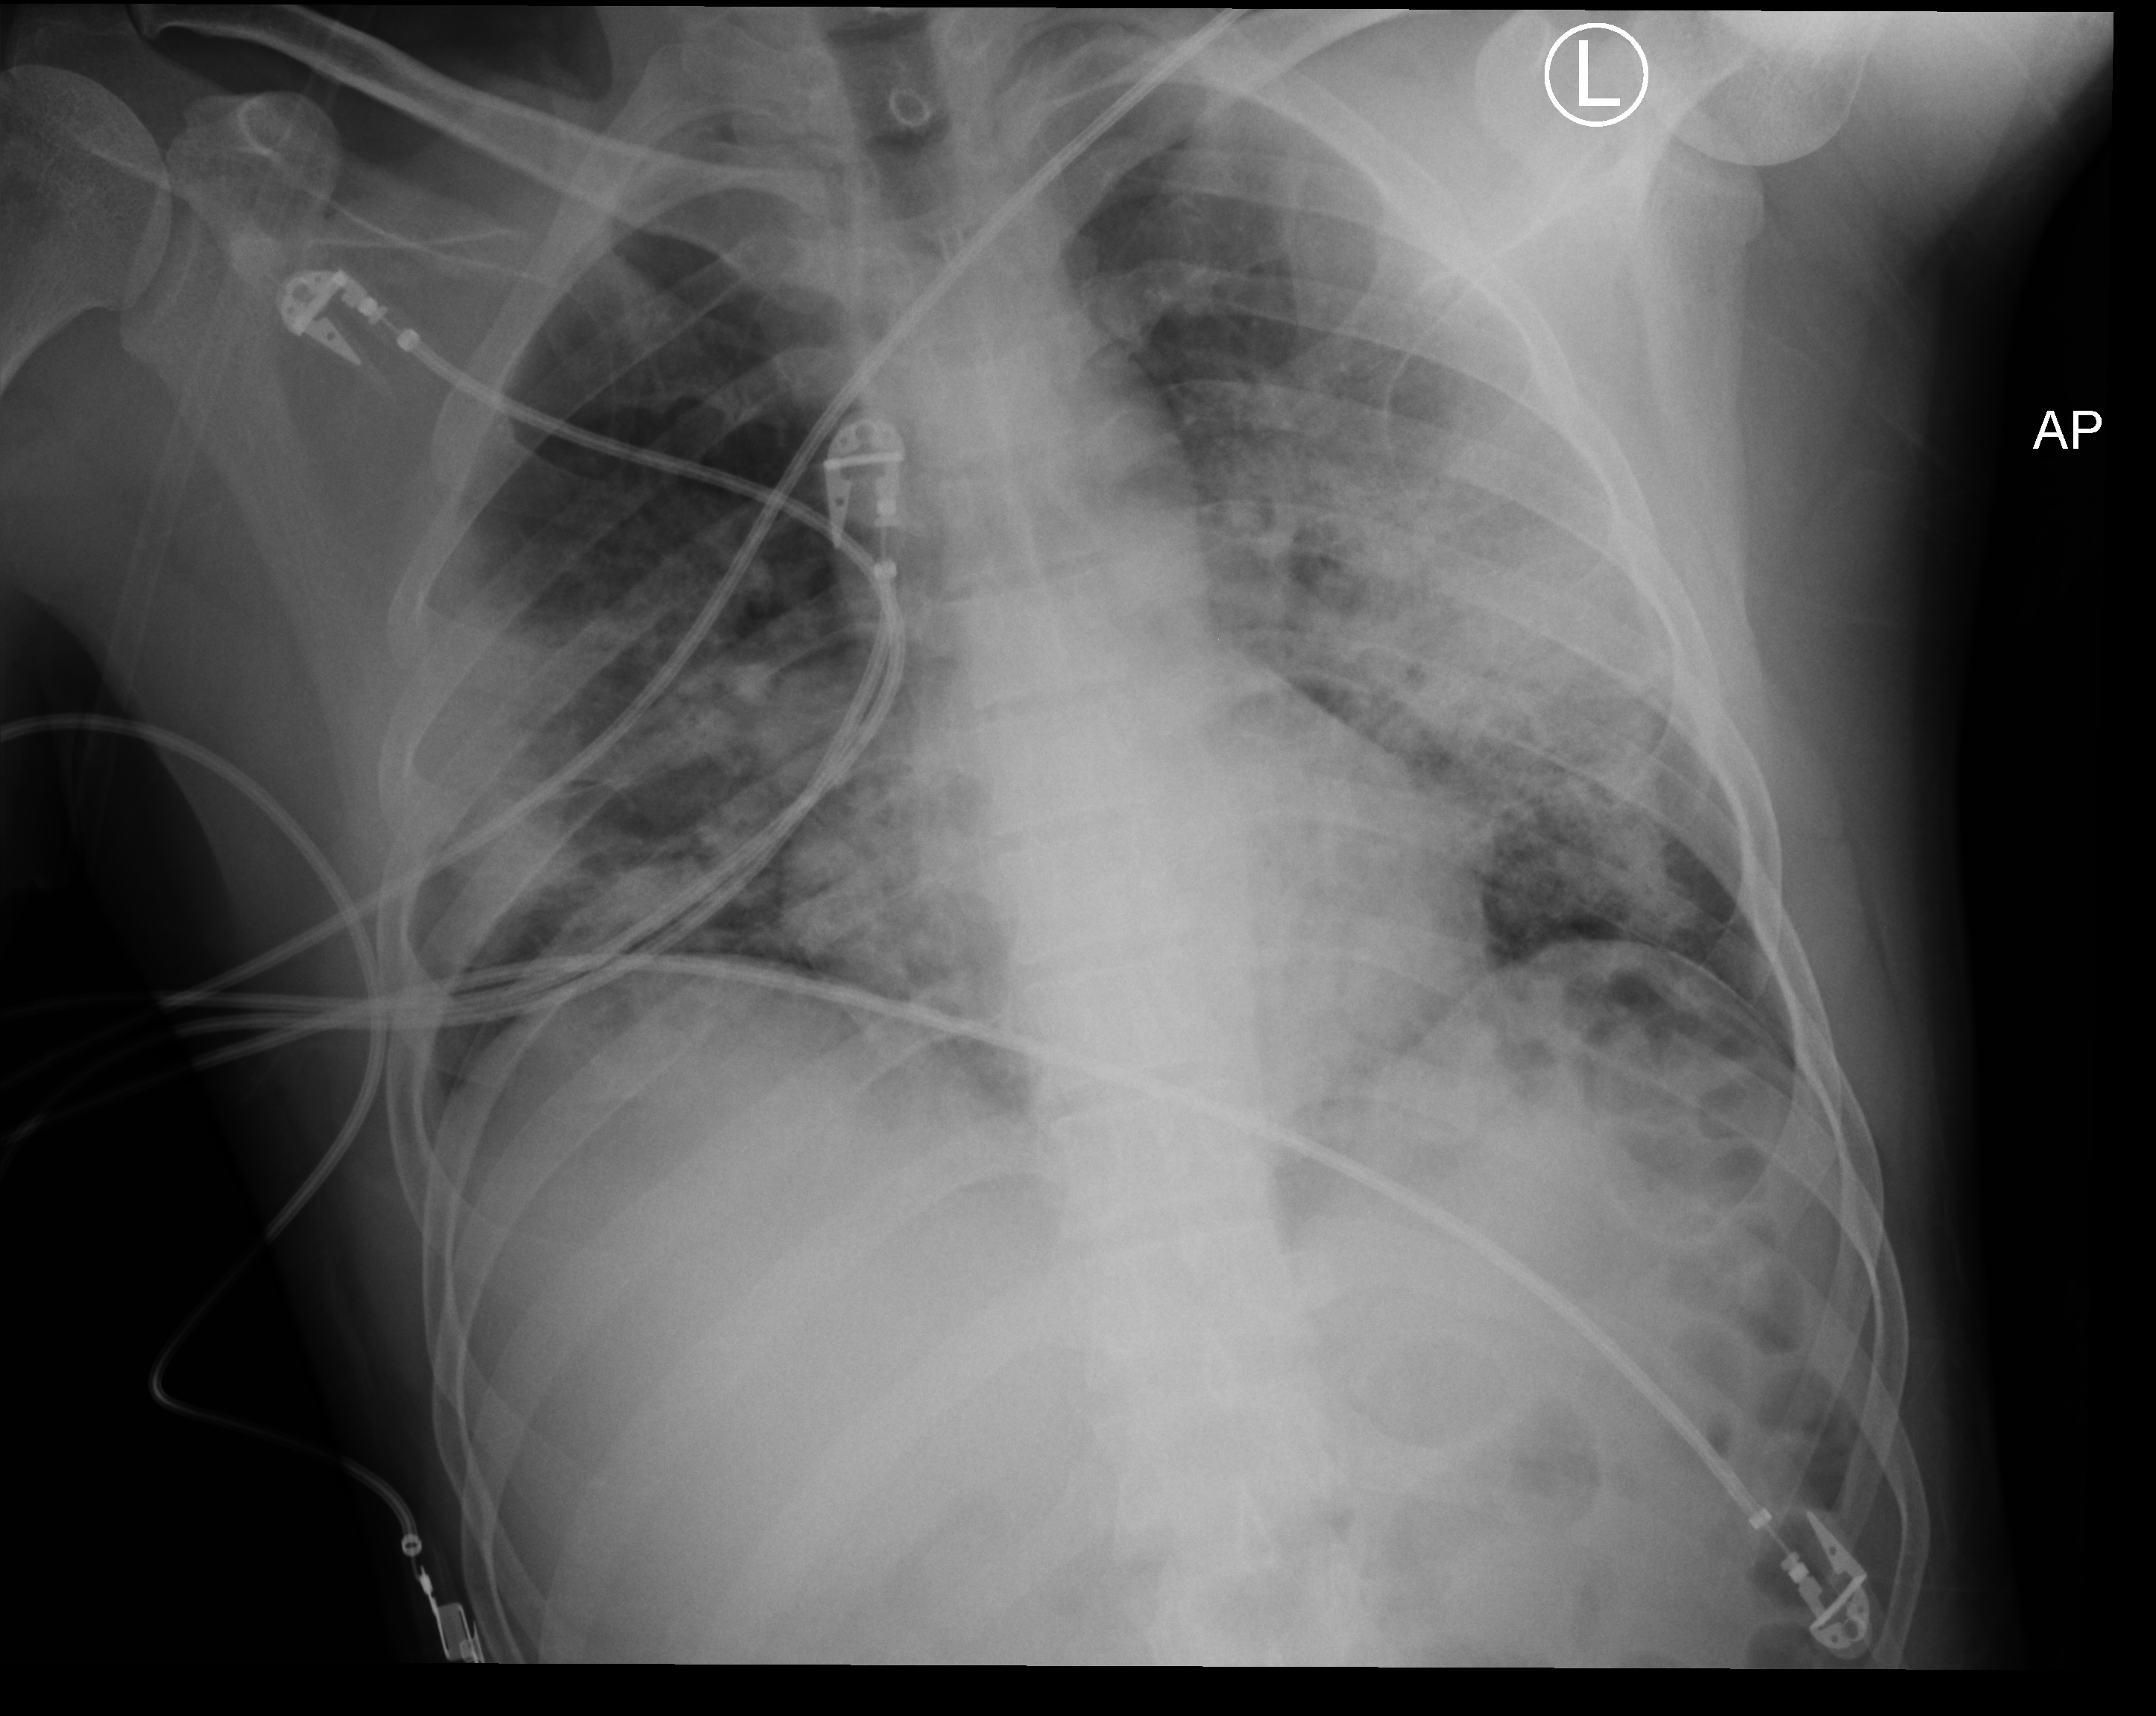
Chest X-ray, frontal view.
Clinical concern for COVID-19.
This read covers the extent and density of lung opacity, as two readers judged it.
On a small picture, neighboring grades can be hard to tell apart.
Right lung: mixed opacity, mostly consolidation, involving 25–75% (readers differ). Left lung: mixed opacity, mostly consolidation, involving 51–75%.